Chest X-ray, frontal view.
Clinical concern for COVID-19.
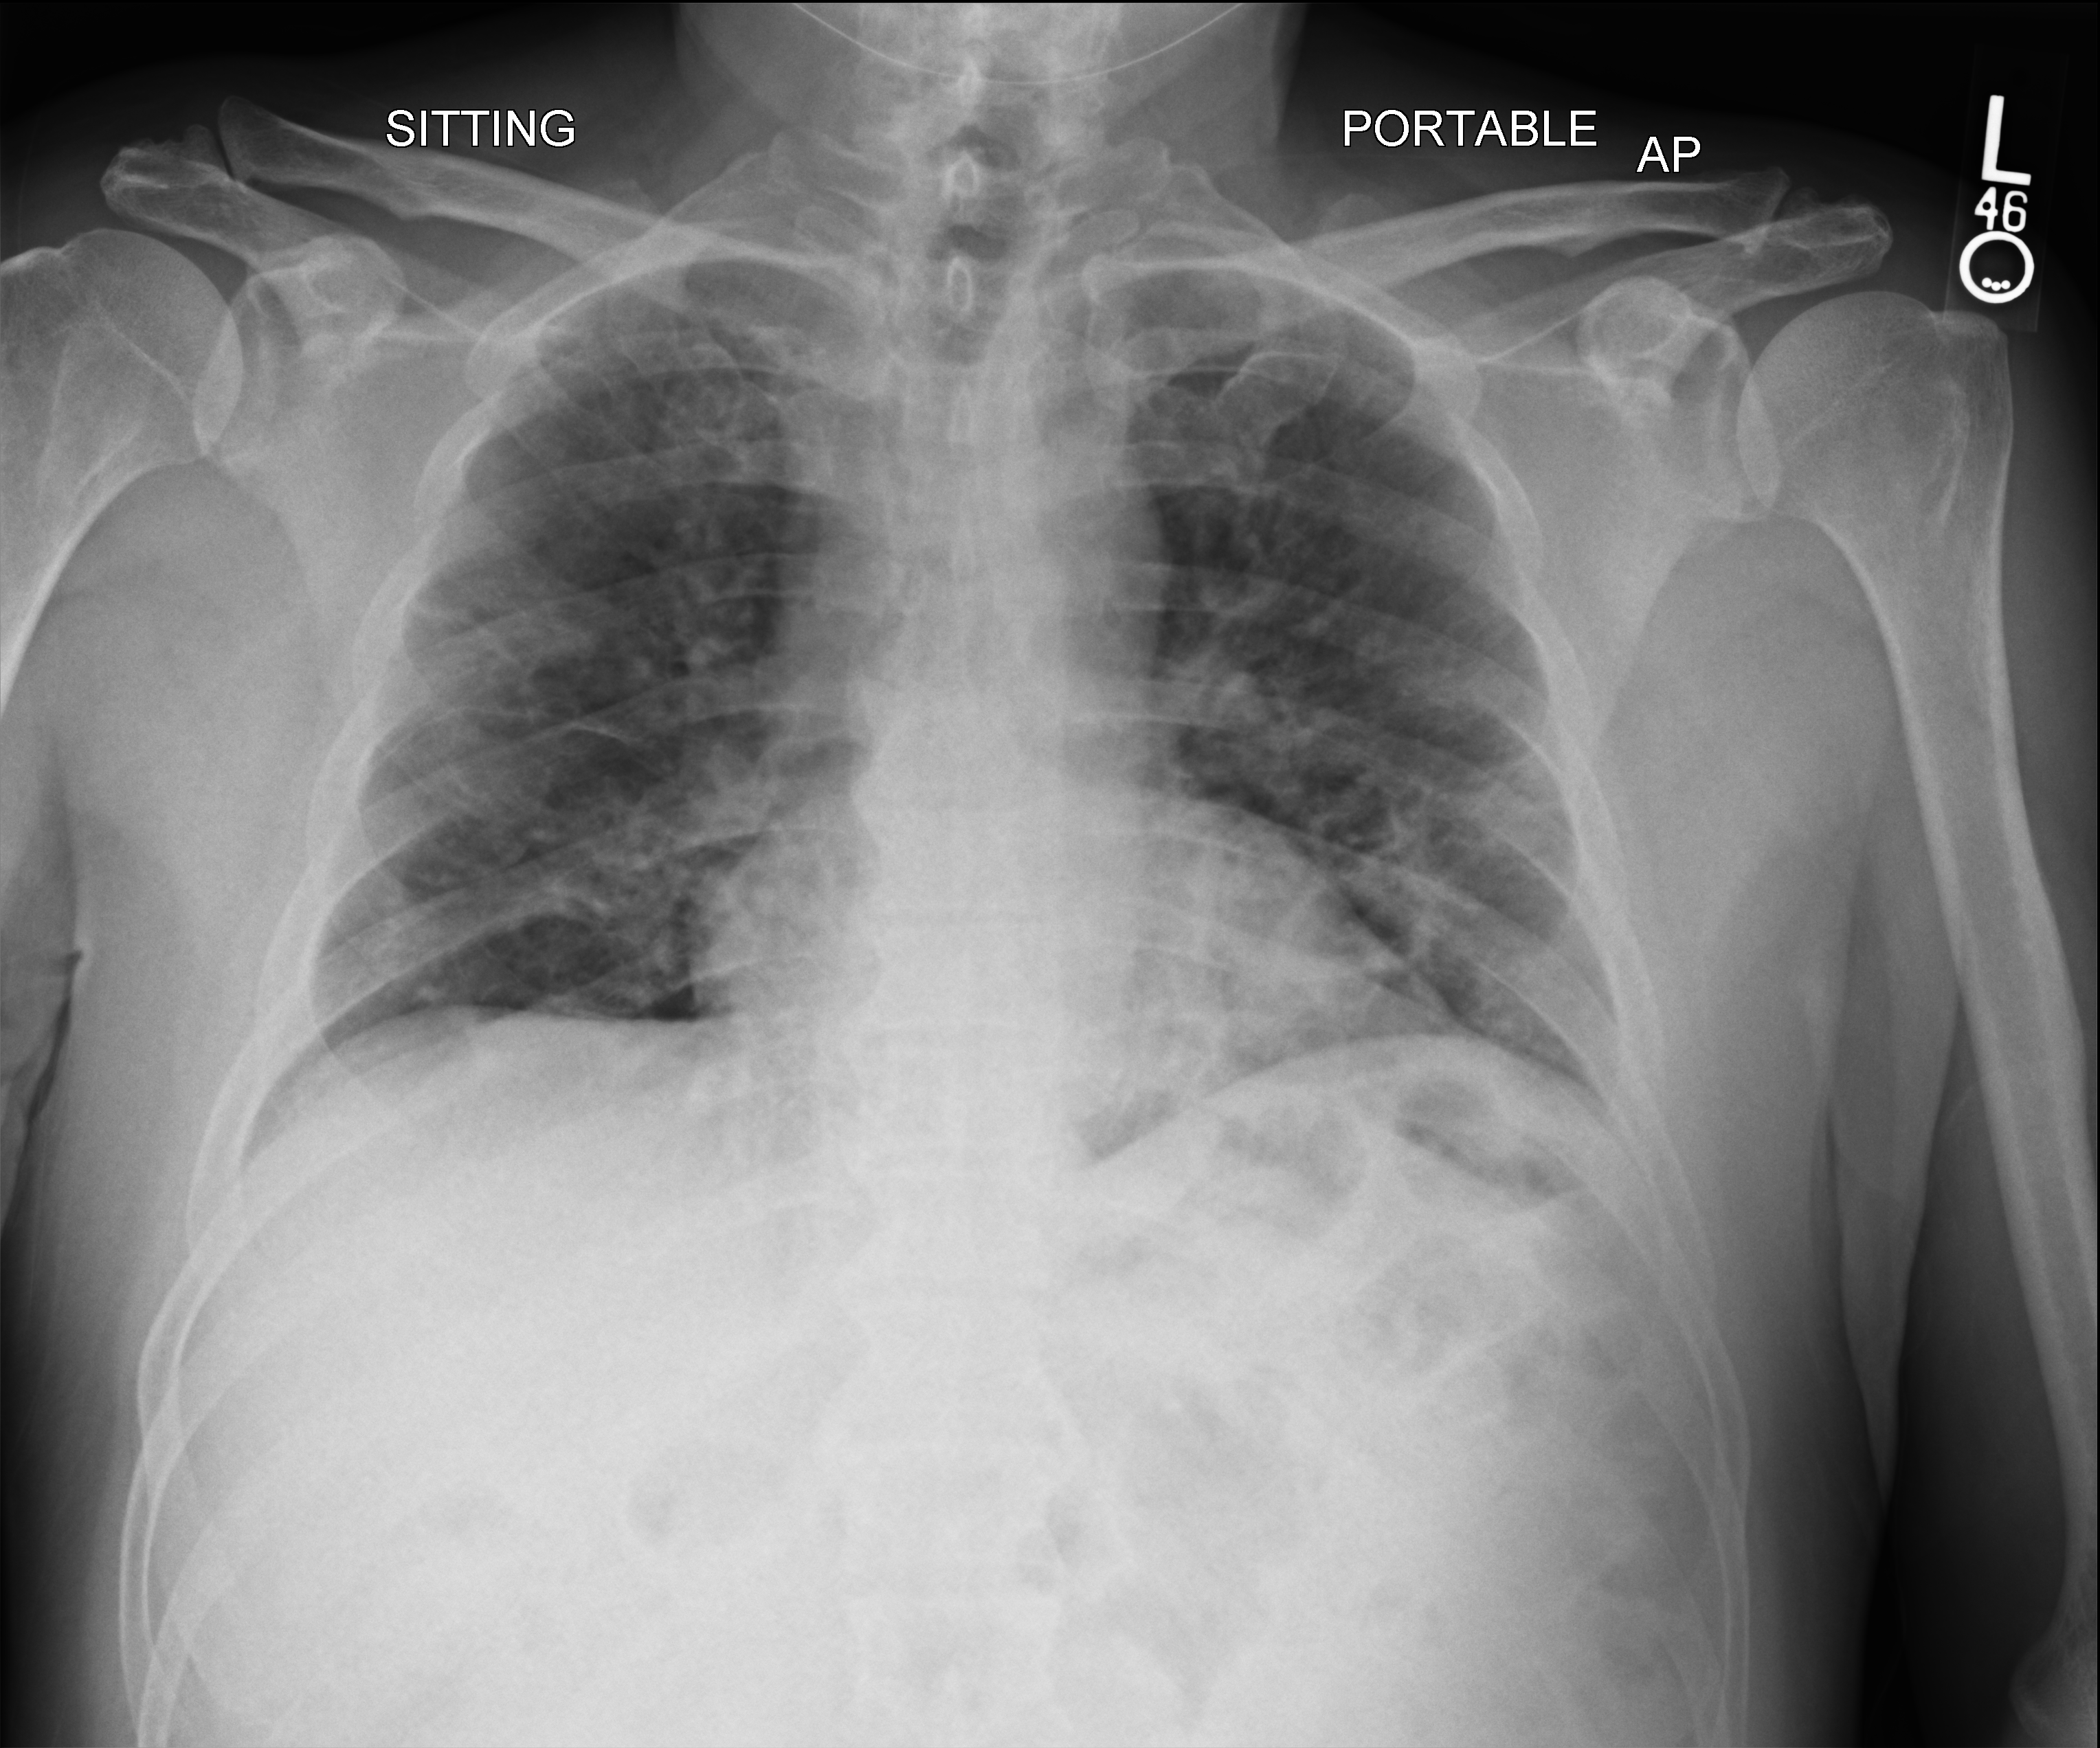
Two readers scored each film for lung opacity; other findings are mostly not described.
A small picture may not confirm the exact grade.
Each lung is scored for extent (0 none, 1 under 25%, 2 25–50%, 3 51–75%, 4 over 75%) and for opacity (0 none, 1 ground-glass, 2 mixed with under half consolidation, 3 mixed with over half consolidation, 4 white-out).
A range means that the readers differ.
Right lung extent 2, opacity 1–2; left lung extent 2–3, opacity 2. Mean totals: extent 4.5 of 8, opacity 3.5 of 8.